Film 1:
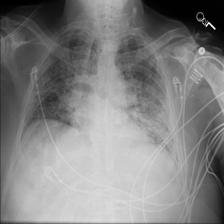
Chest X-ray, frontal view.
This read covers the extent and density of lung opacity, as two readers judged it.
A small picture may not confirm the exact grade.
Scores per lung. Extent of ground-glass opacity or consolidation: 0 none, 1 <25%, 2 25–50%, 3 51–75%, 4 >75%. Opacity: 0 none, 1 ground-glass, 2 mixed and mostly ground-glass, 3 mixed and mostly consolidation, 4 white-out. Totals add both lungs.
{"reads": [{"right_extent": 4, "right_opacity": 1, "left_extent": 3, "left_opacity": 3}, {"right_extent": 4, "right_opacity": 1, "left_extent": 2, "left_opacity": 3}]}
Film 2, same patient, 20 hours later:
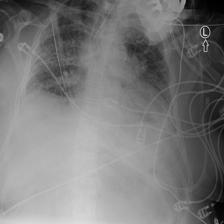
{"reads": [{"right_extent": 4, "right_opacity": 1, "left_extent": 3, "left_opacity": 2}, {"right_extent": 4, "right_opacity": 1, "left_extent": 2, "left_opacity": 2}]}
Mean total extent is 6.5 of 8 on both the first and the last film.